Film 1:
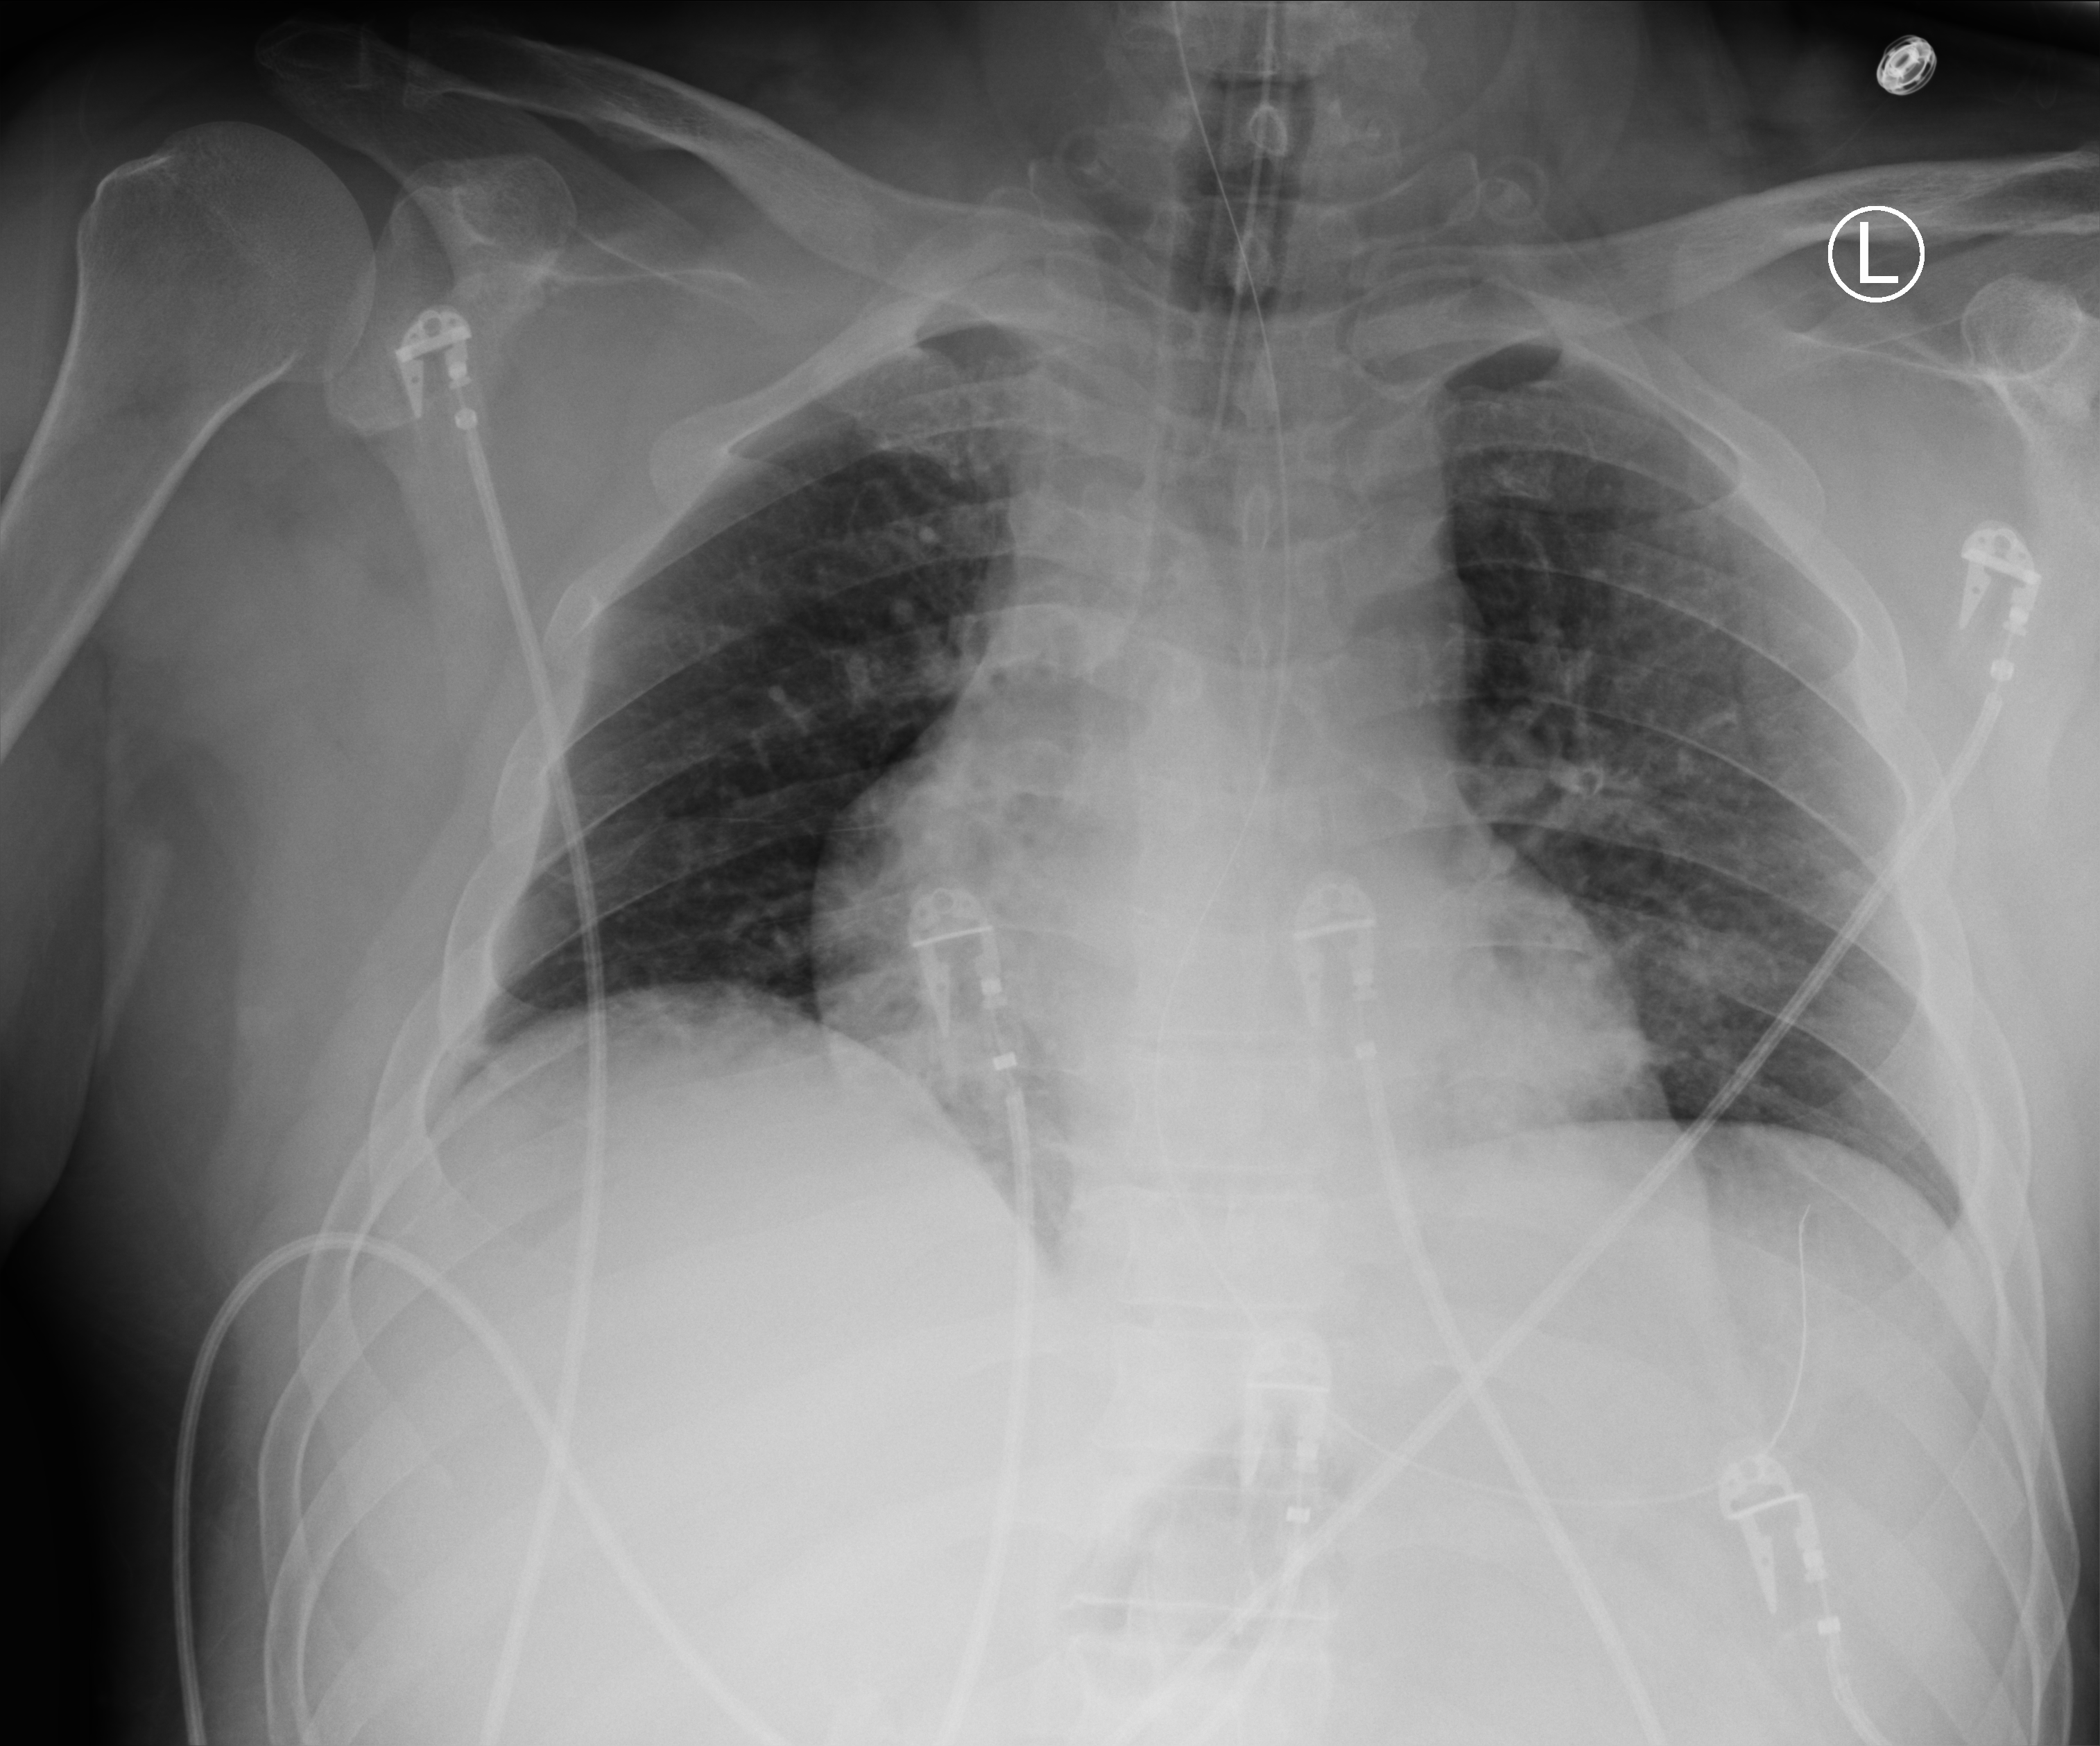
Frontal chest radiograph.
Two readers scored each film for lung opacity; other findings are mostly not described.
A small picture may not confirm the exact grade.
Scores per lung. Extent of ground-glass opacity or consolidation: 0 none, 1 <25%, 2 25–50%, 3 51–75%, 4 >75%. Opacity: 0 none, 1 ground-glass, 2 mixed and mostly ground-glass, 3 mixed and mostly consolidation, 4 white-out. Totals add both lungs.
{"reads": [{"right_extent": 0, "right_opacity": 0, "left_extent": 1, "left_opacity": 1}, {"right_extent": 0, "right_opacity": 0, "left_extent": 3, "left_opacity": 2}]}
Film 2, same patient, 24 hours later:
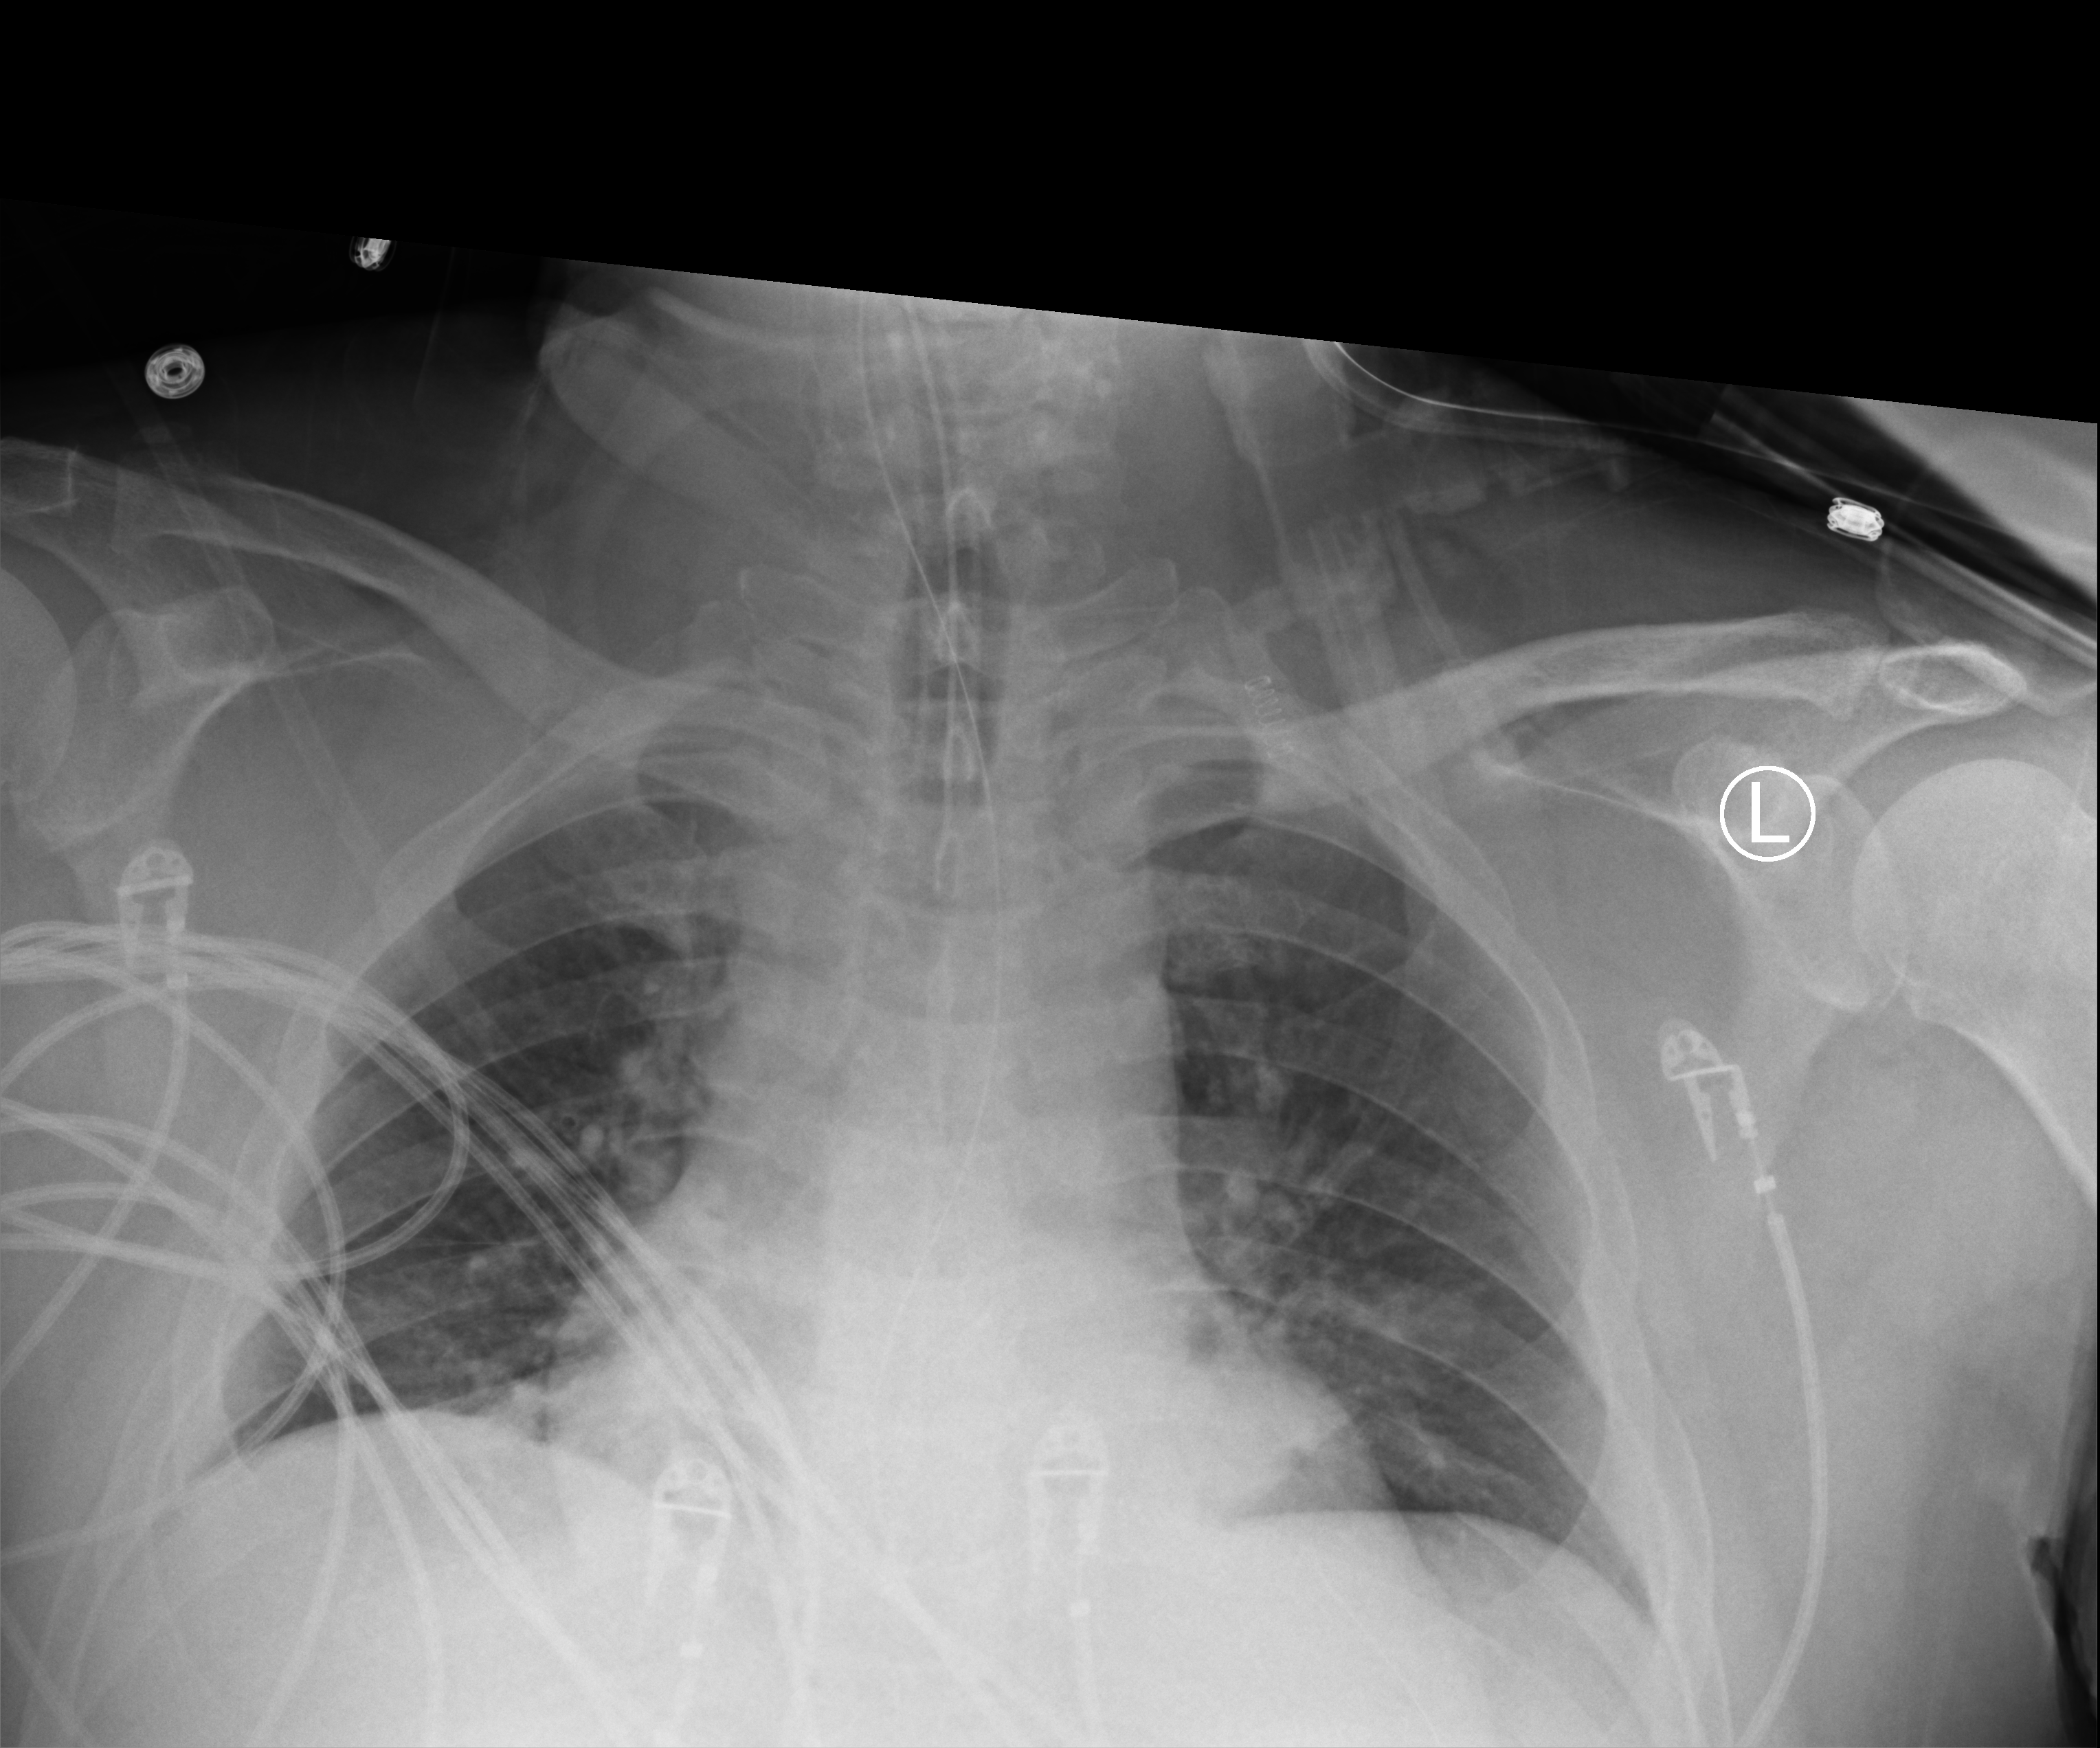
{"reads": [{"right_extent": 0, "right_opacity": 0, "left_extent": 1, "left_opacity": 2}, {"right_extent": 0, "right_opacity": 0, "left_extent": 3, "left_opacity": 2}]}
The first and last films have the same mean total extent, 2 of 8.